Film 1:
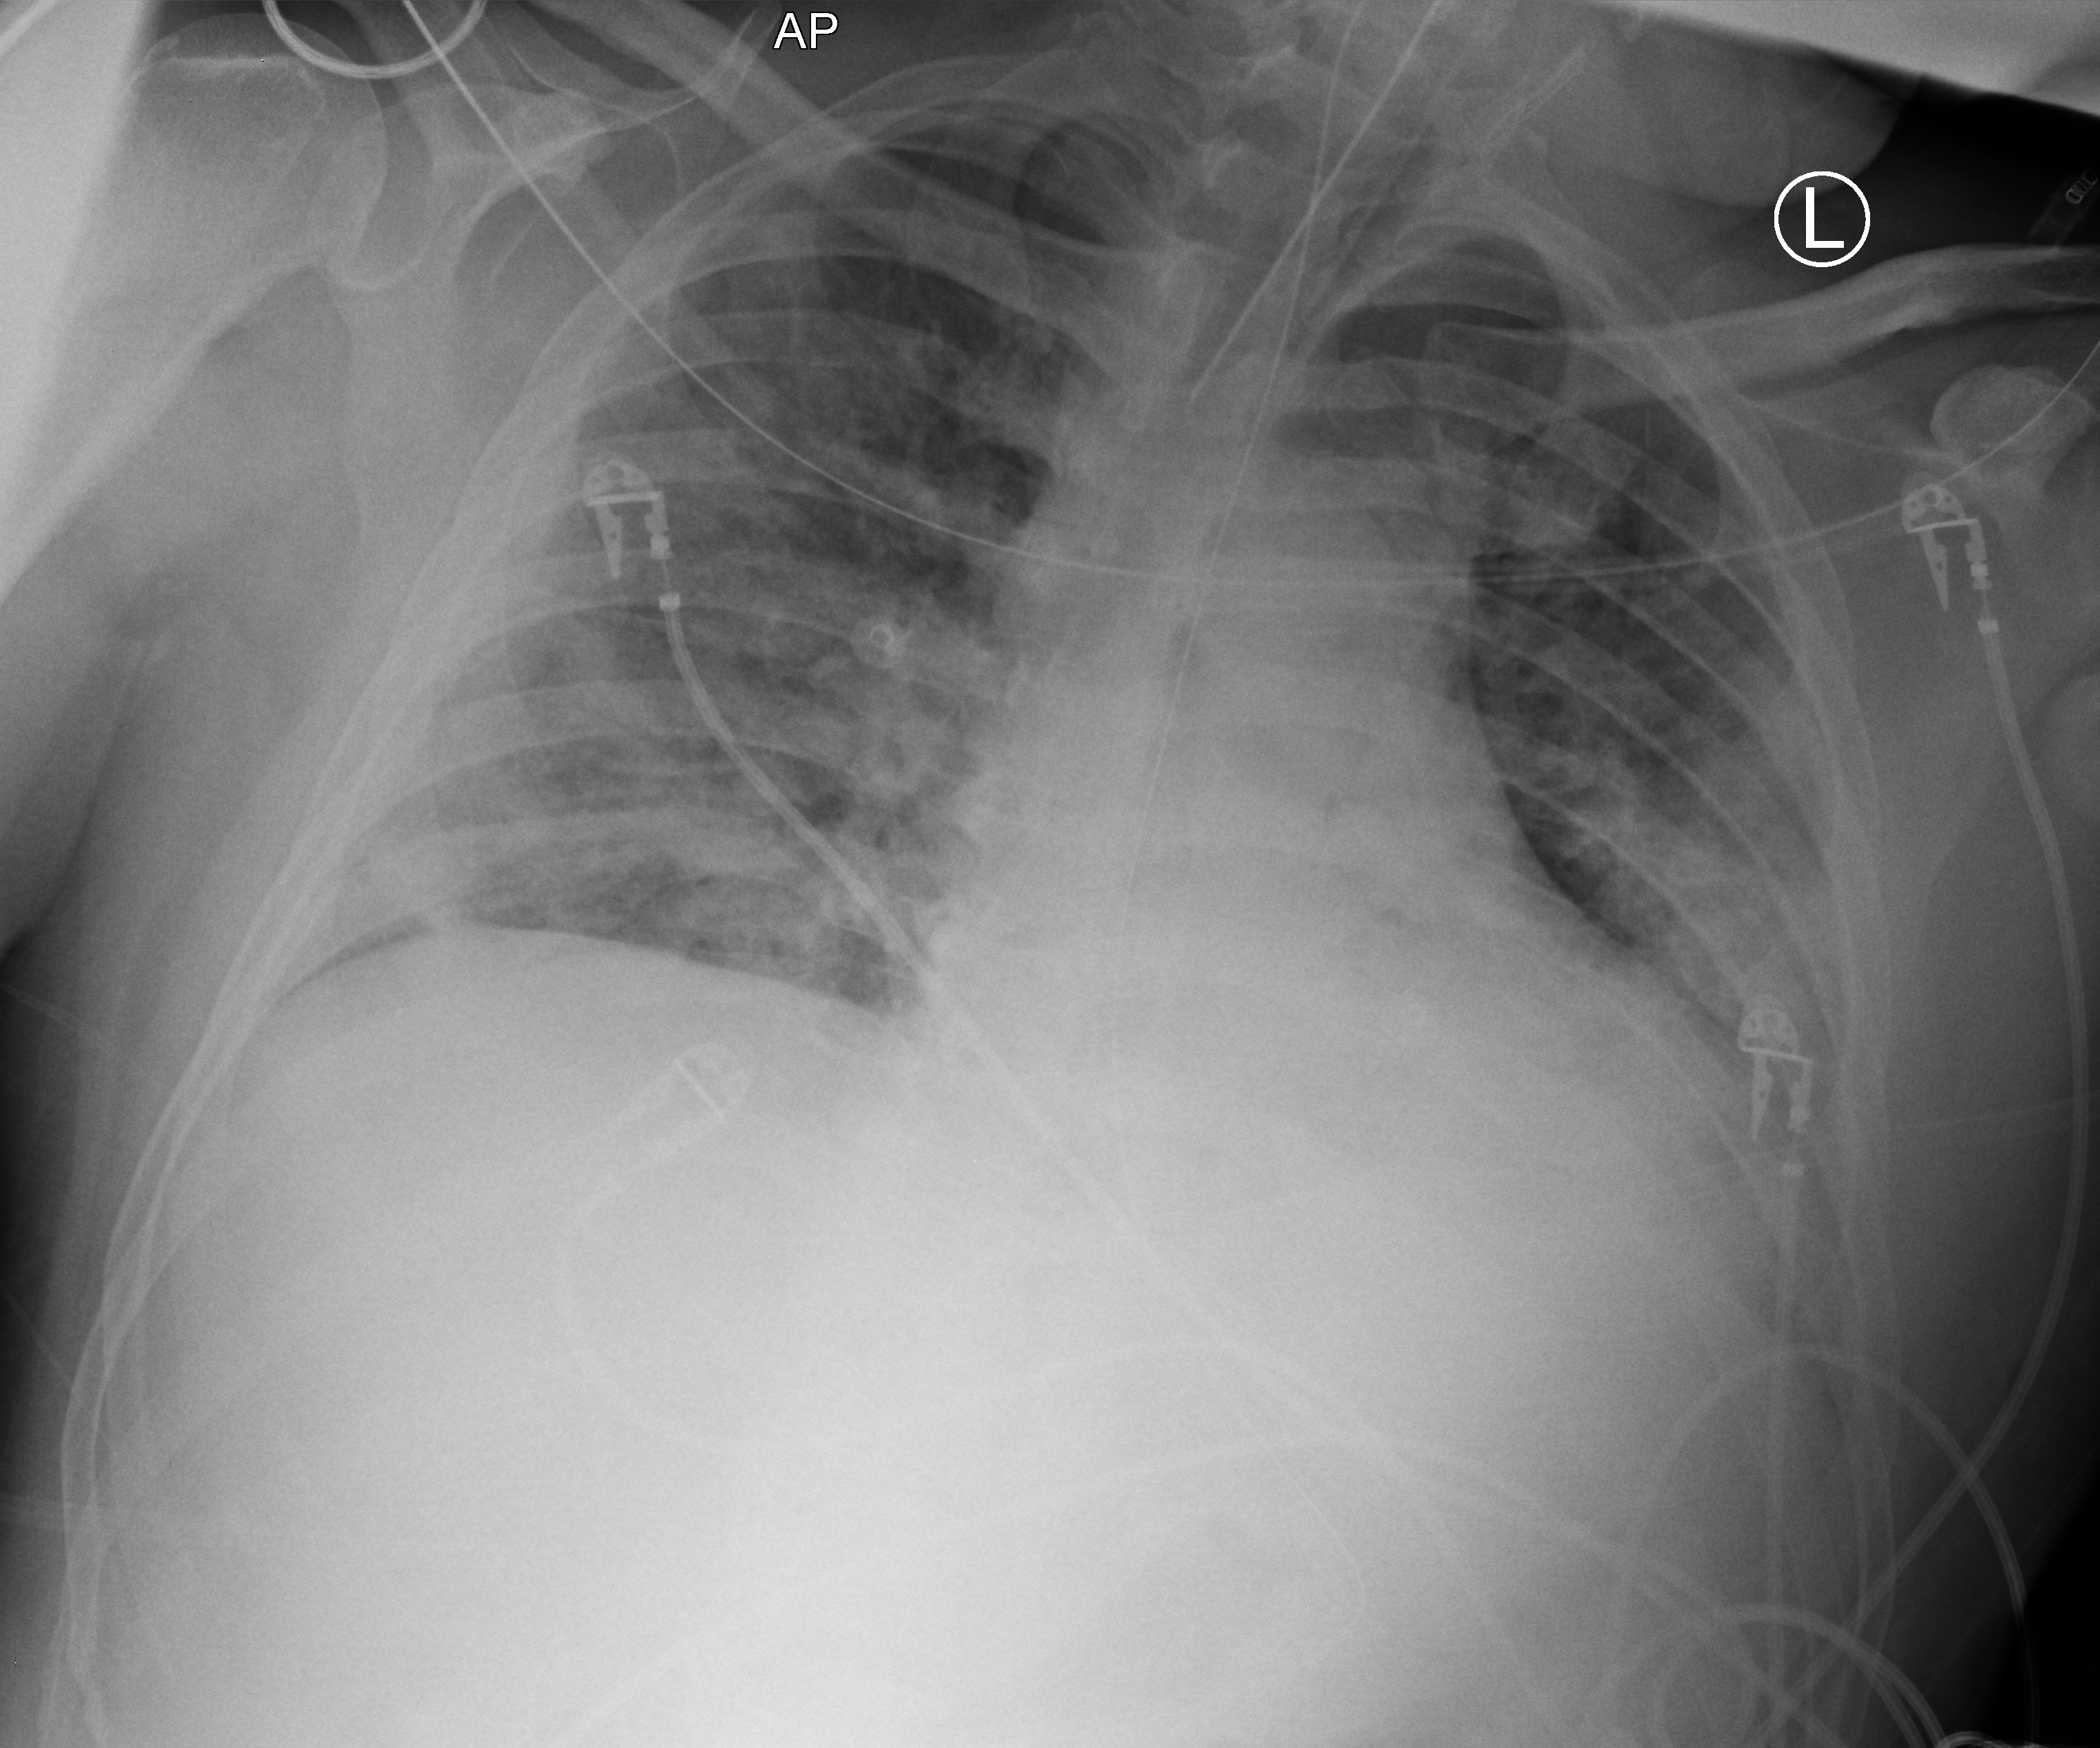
Frontal chest radiograph.
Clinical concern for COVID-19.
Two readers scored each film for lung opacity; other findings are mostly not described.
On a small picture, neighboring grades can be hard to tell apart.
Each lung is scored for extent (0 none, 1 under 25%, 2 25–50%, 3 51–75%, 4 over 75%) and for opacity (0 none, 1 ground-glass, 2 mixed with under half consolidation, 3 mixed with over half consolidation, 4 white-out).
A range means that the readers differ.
Right lung extent 3–4, opacity 2; left lung extent 3, opacity 2. Mean totals: extent 6.5 of 8, opacity 4 of 8.
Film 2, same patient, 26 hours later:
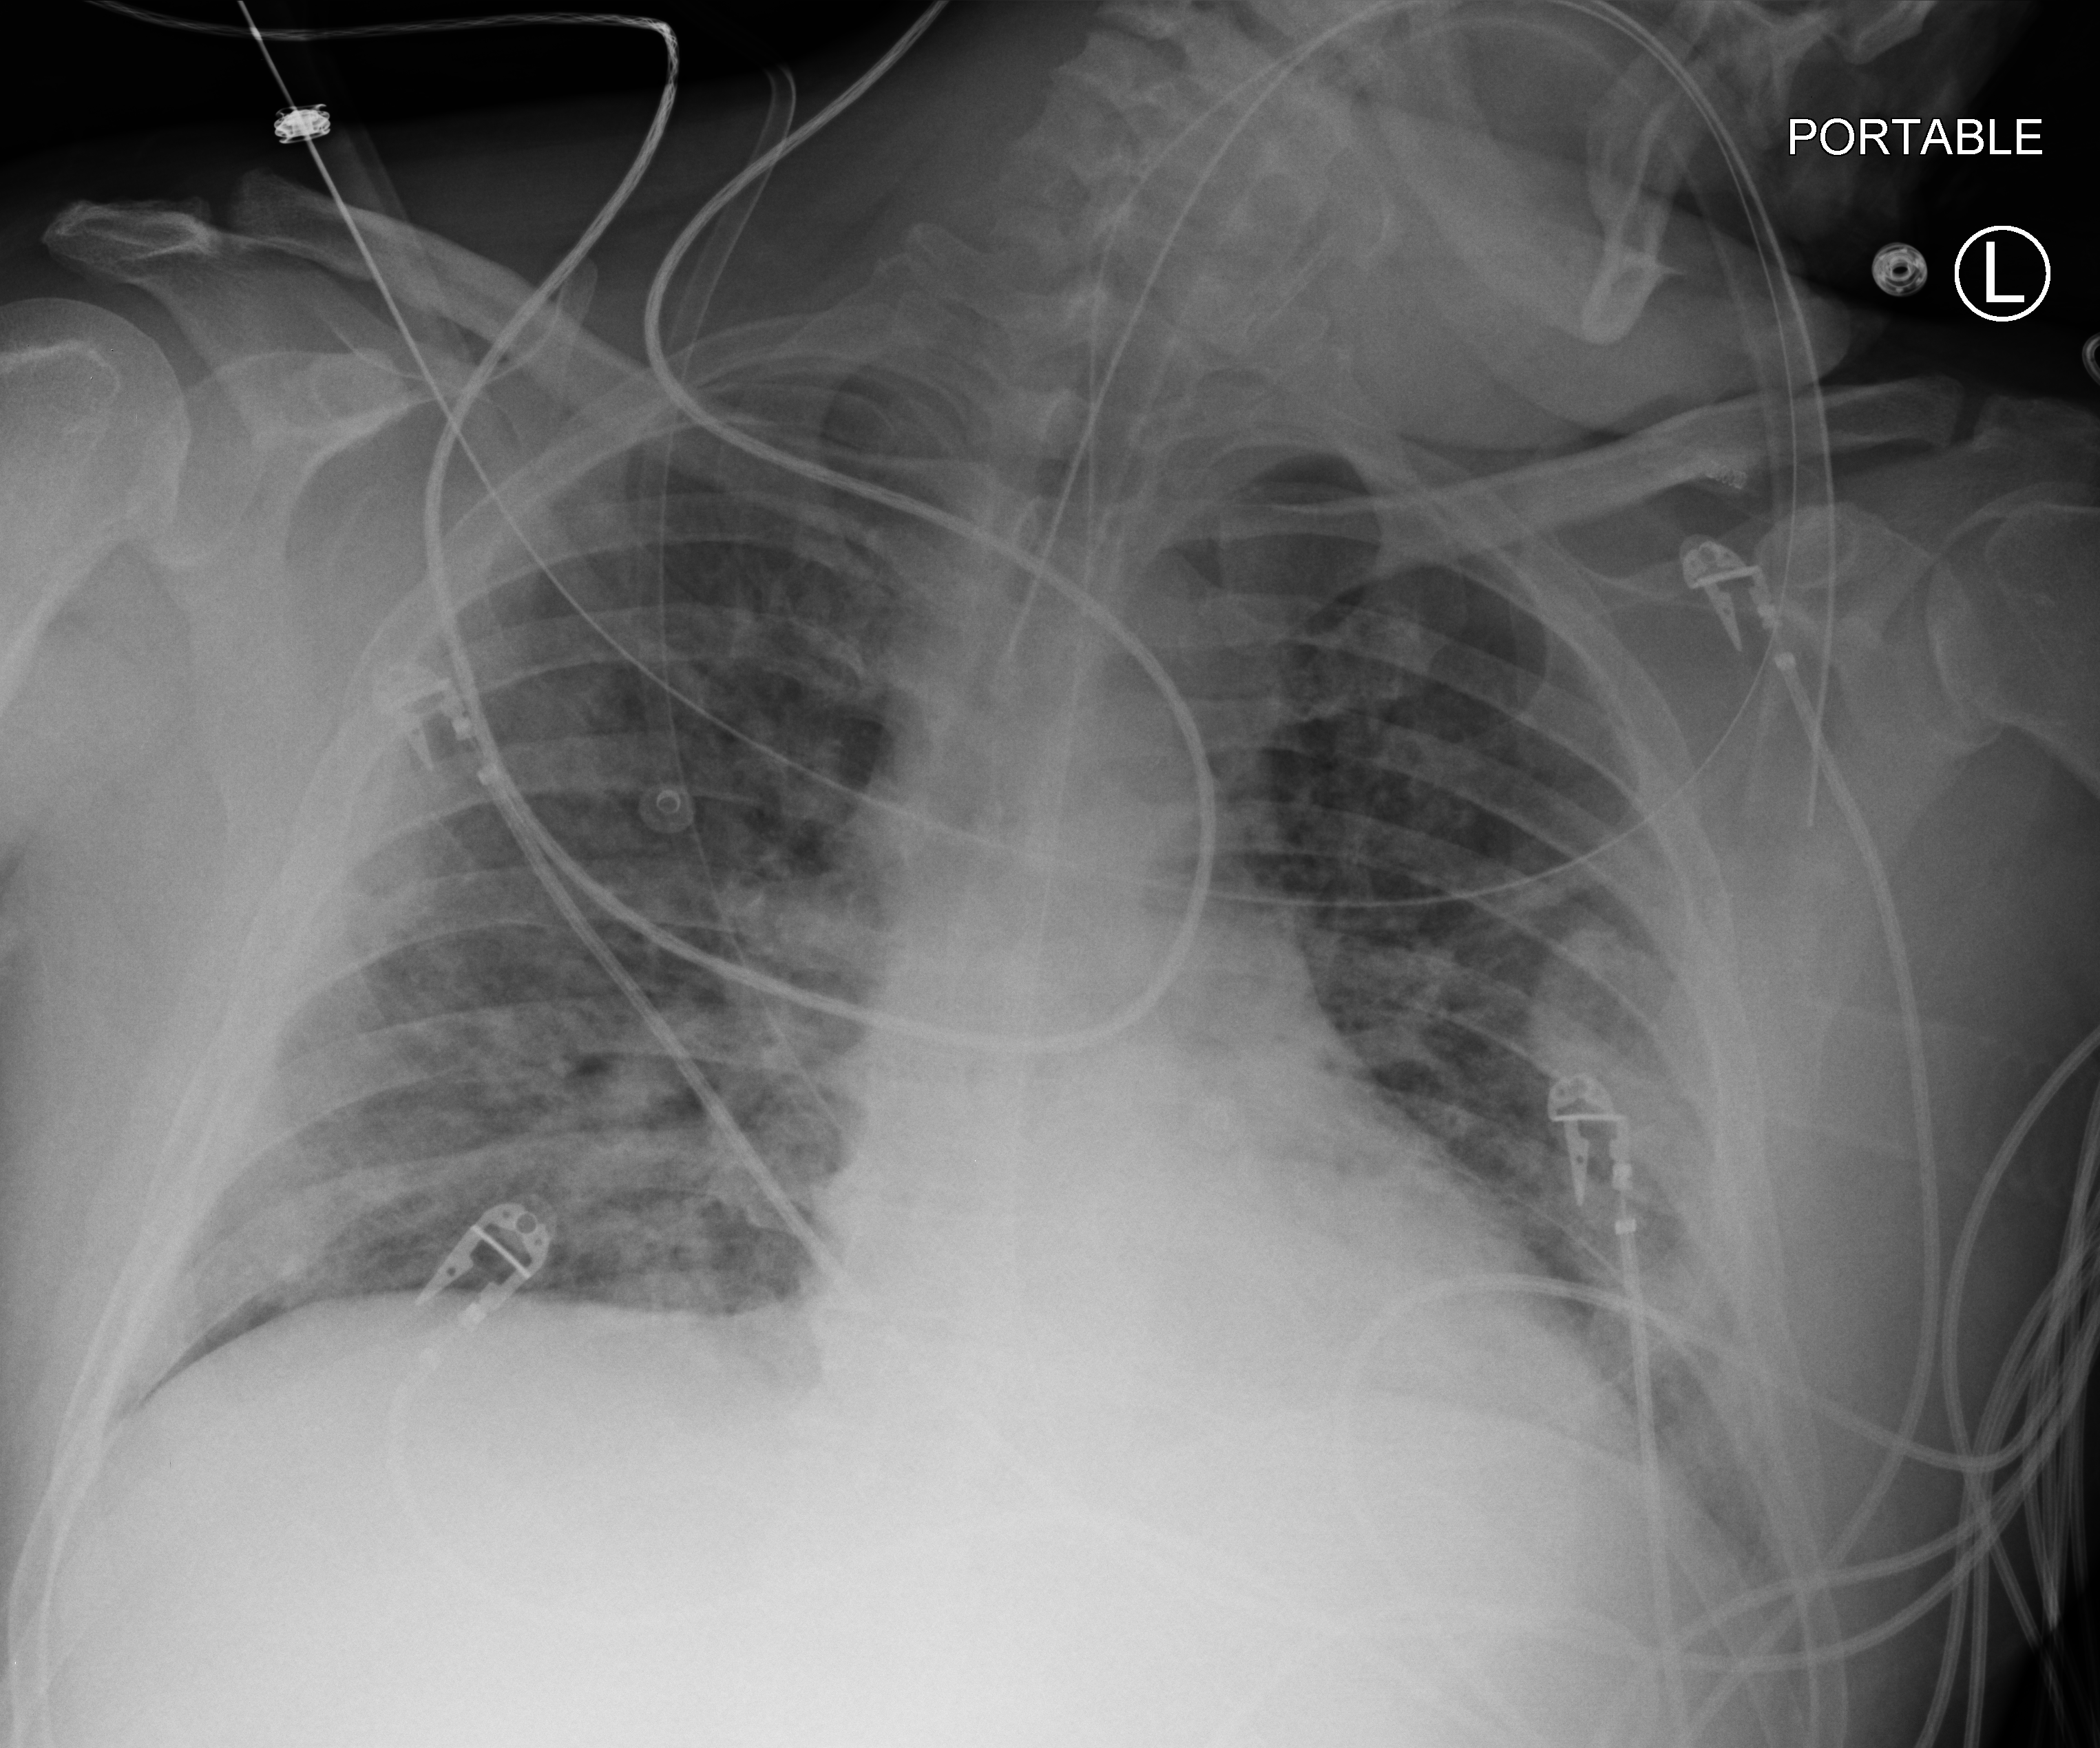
Right lung extent 3–4, opacity 1–2; left lung extent 2–3, opacity 1–2. Mean totals: extent 6 of 8, opacity 3 of 8.
Mean total extent fell from 6.5 of 8 on the first film to 6 on the last.